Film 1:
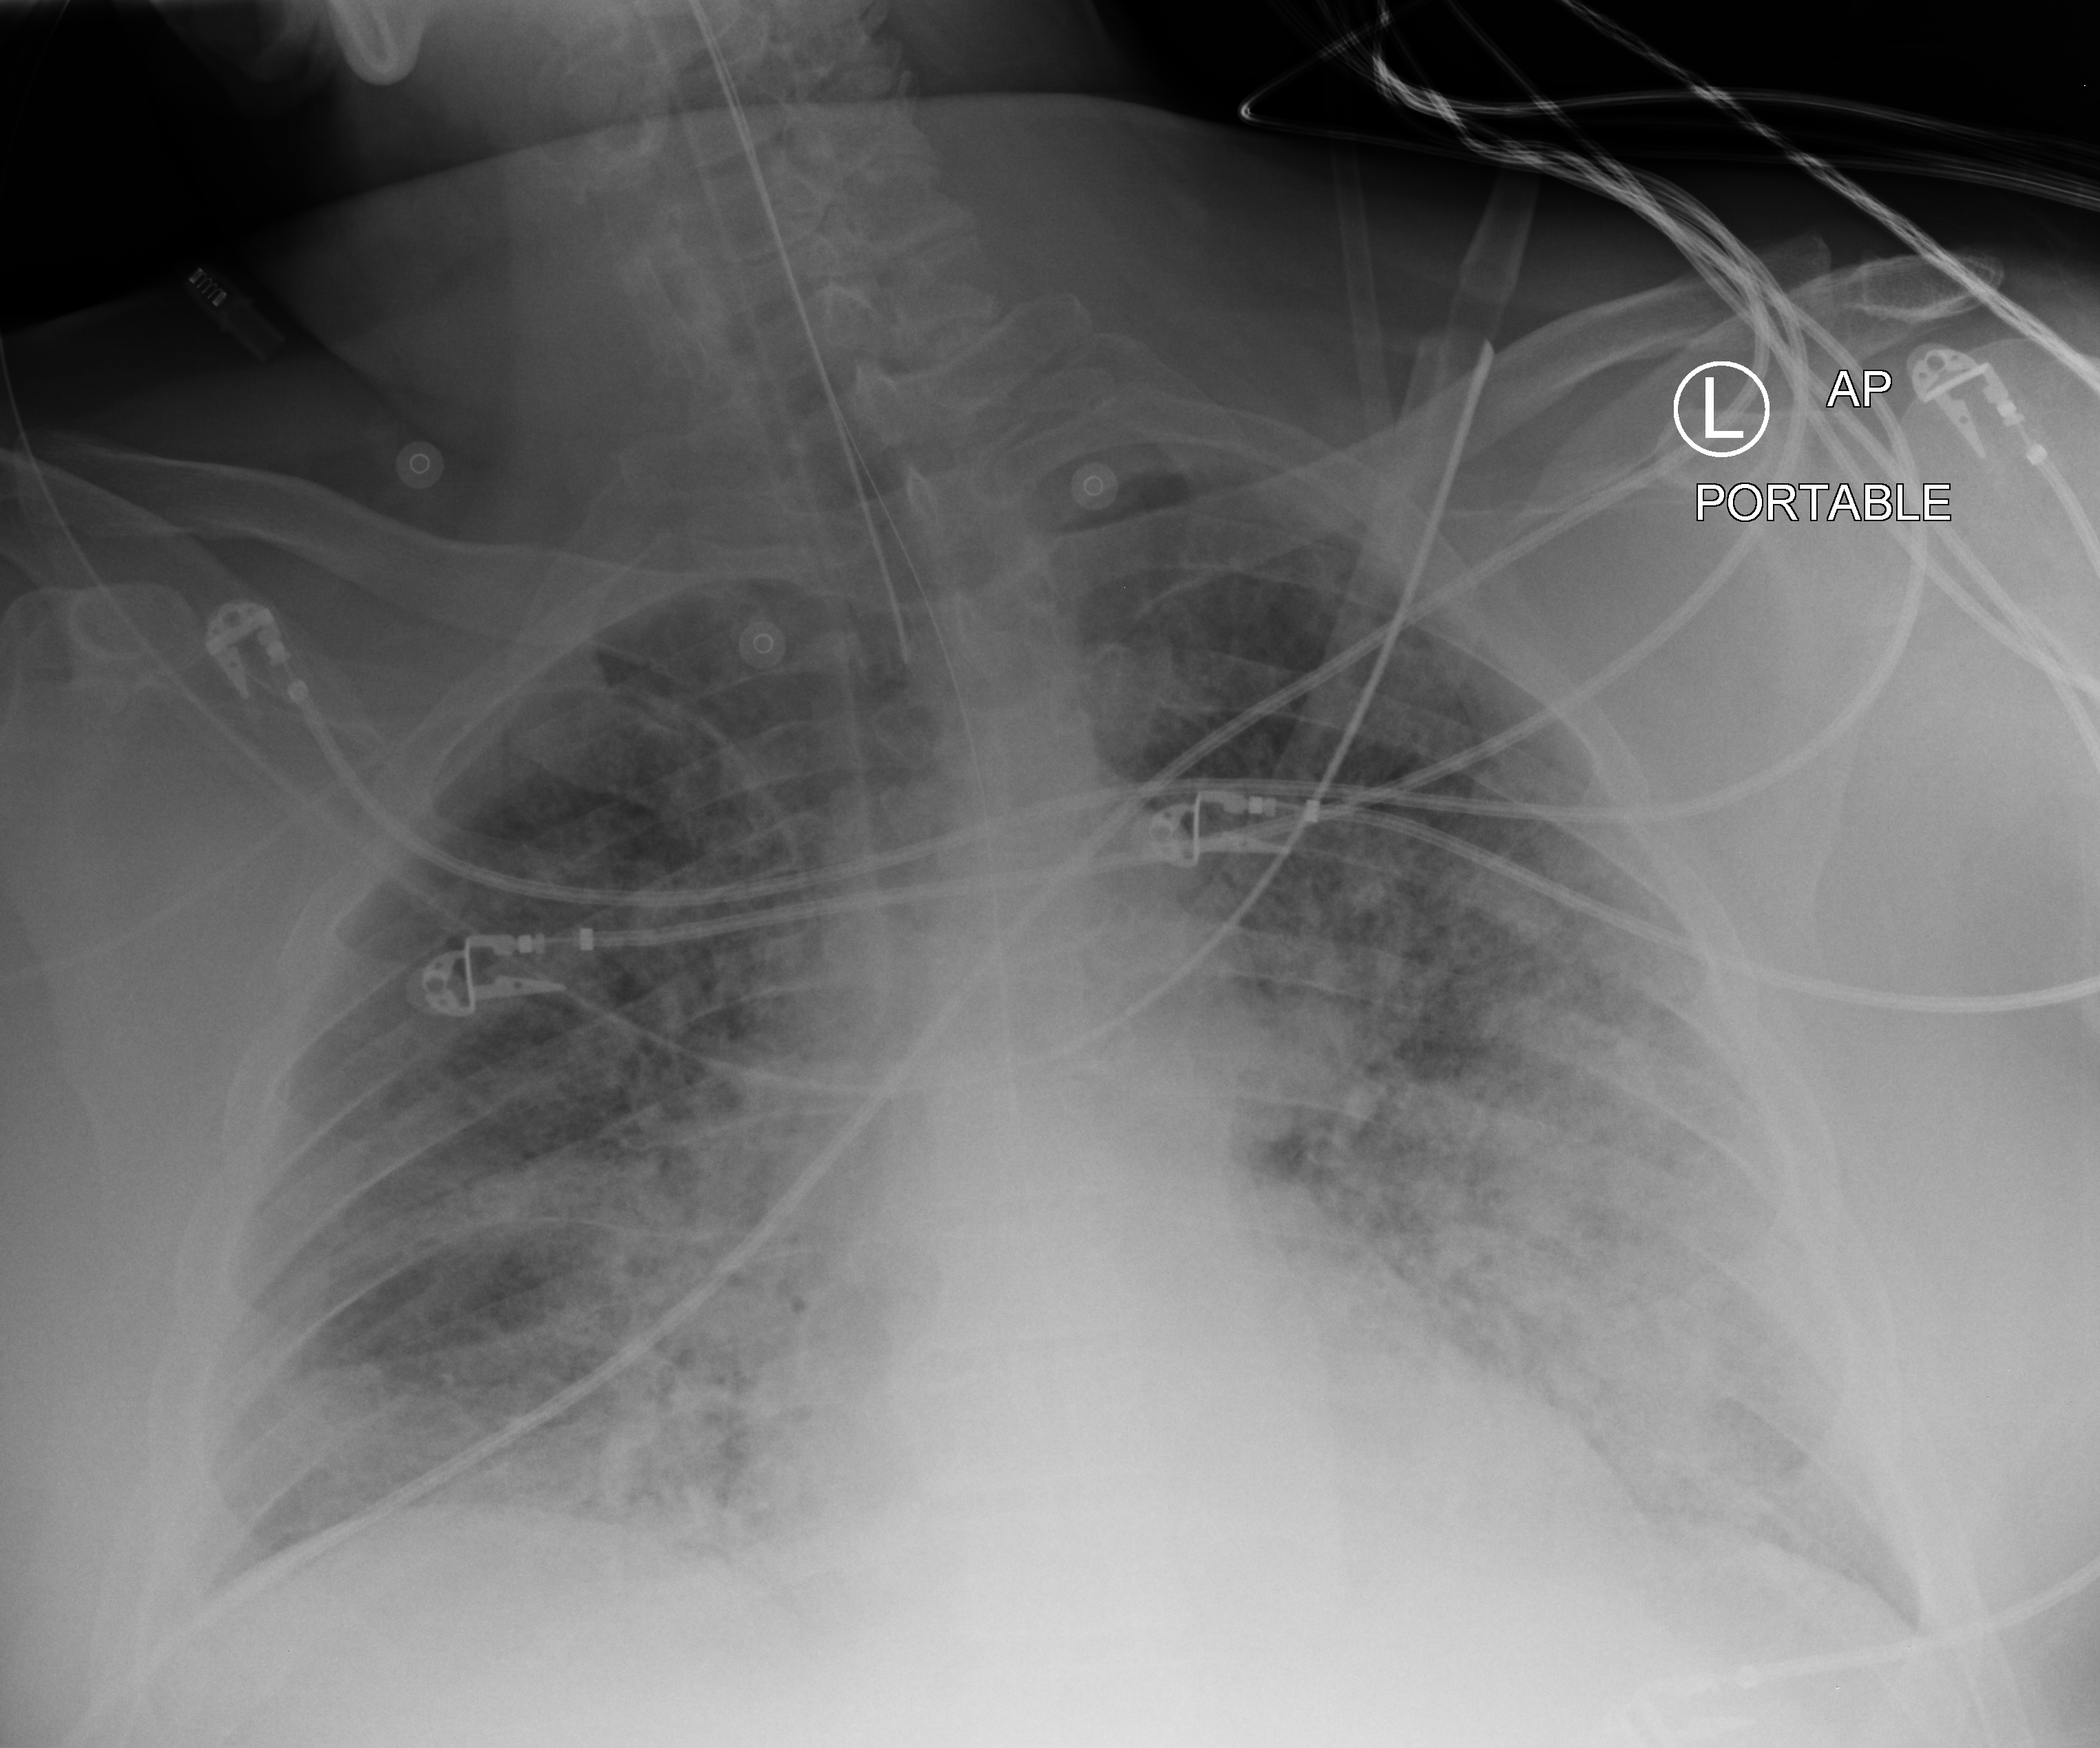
Frontal chest film.
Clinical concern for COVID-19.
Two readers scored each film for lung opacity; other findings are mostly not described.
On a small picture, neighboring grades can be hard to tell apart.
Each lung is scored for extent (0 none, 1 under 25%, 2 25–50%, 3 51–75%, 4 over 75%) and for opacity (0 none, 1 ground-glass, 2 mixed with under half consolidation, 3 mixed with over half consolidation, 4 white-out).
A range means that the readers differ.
Right lung extent 3–4, opacity 2–3; left lung extent 3, opacity 3. Mean totals: extent 6.5 of 8, opacity 5.5 of 8.
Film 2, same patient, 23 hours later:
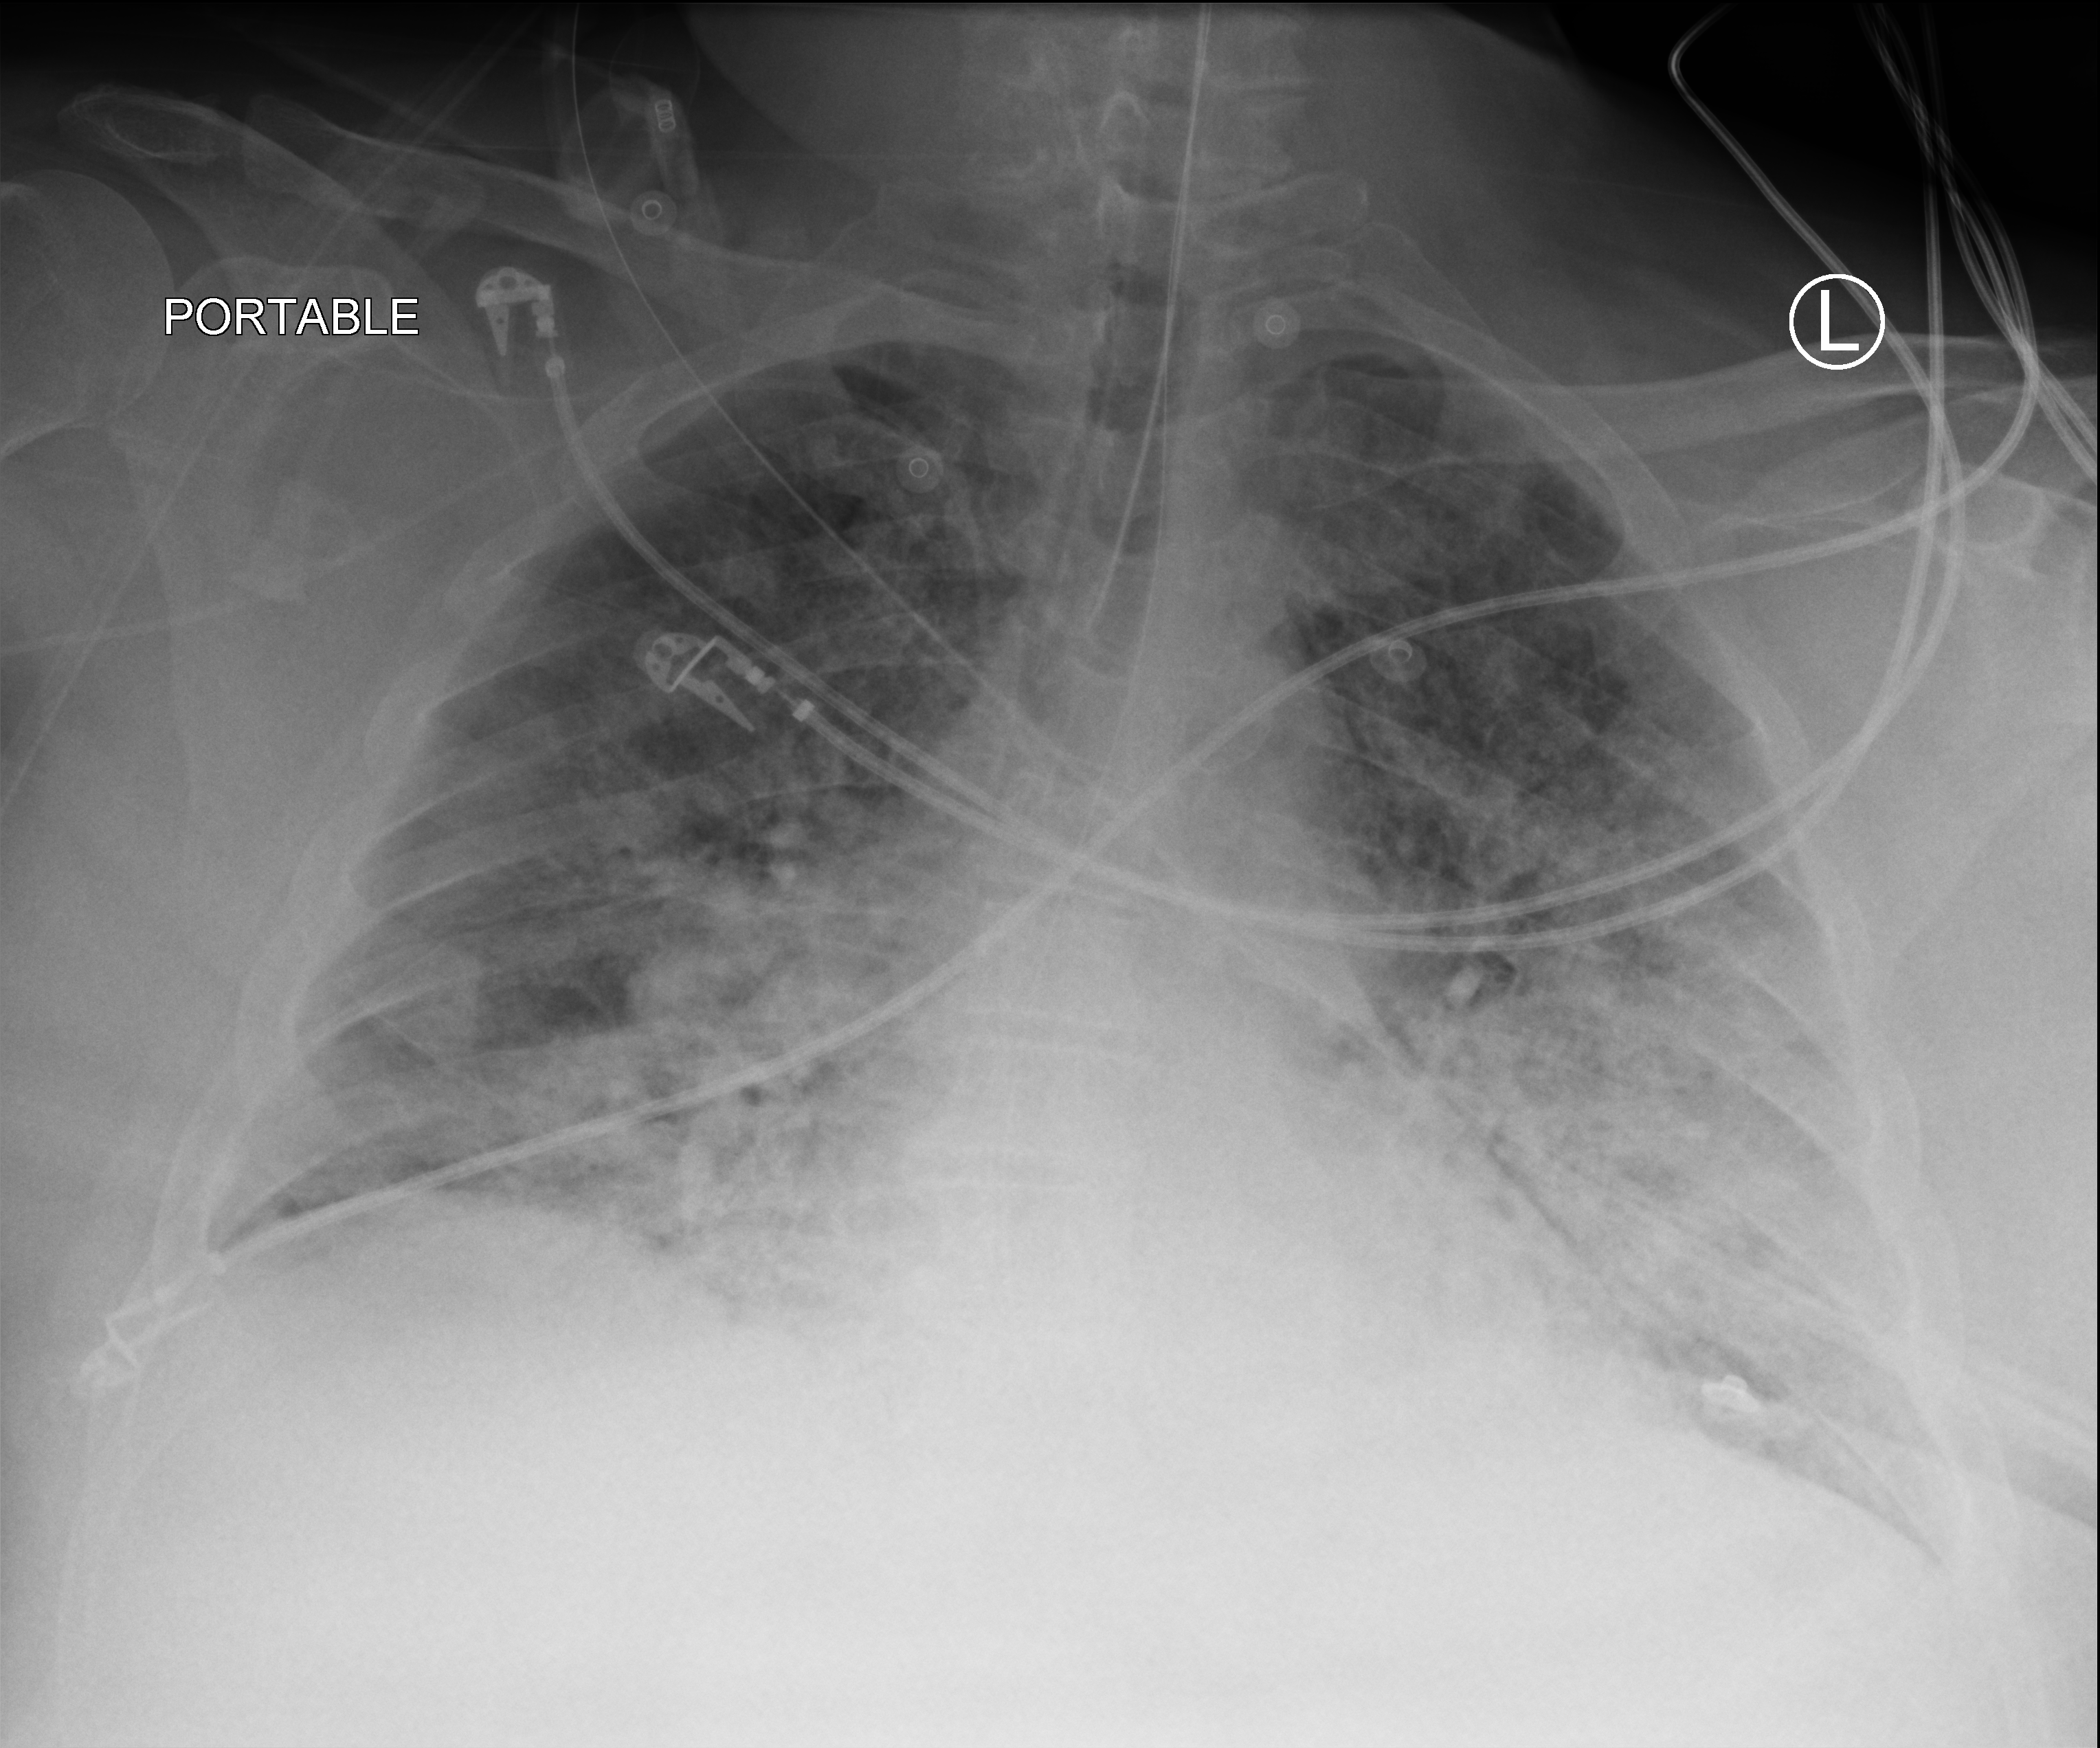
Right lung extent 3–4, opacity 2–3; left lung extent 3–4, opacity 3. Mean totals: extent 7 of 8, opacity 5.5 of 8.
Mean total extent rose from 6.5 of 8 on the first film to 7 on the last.